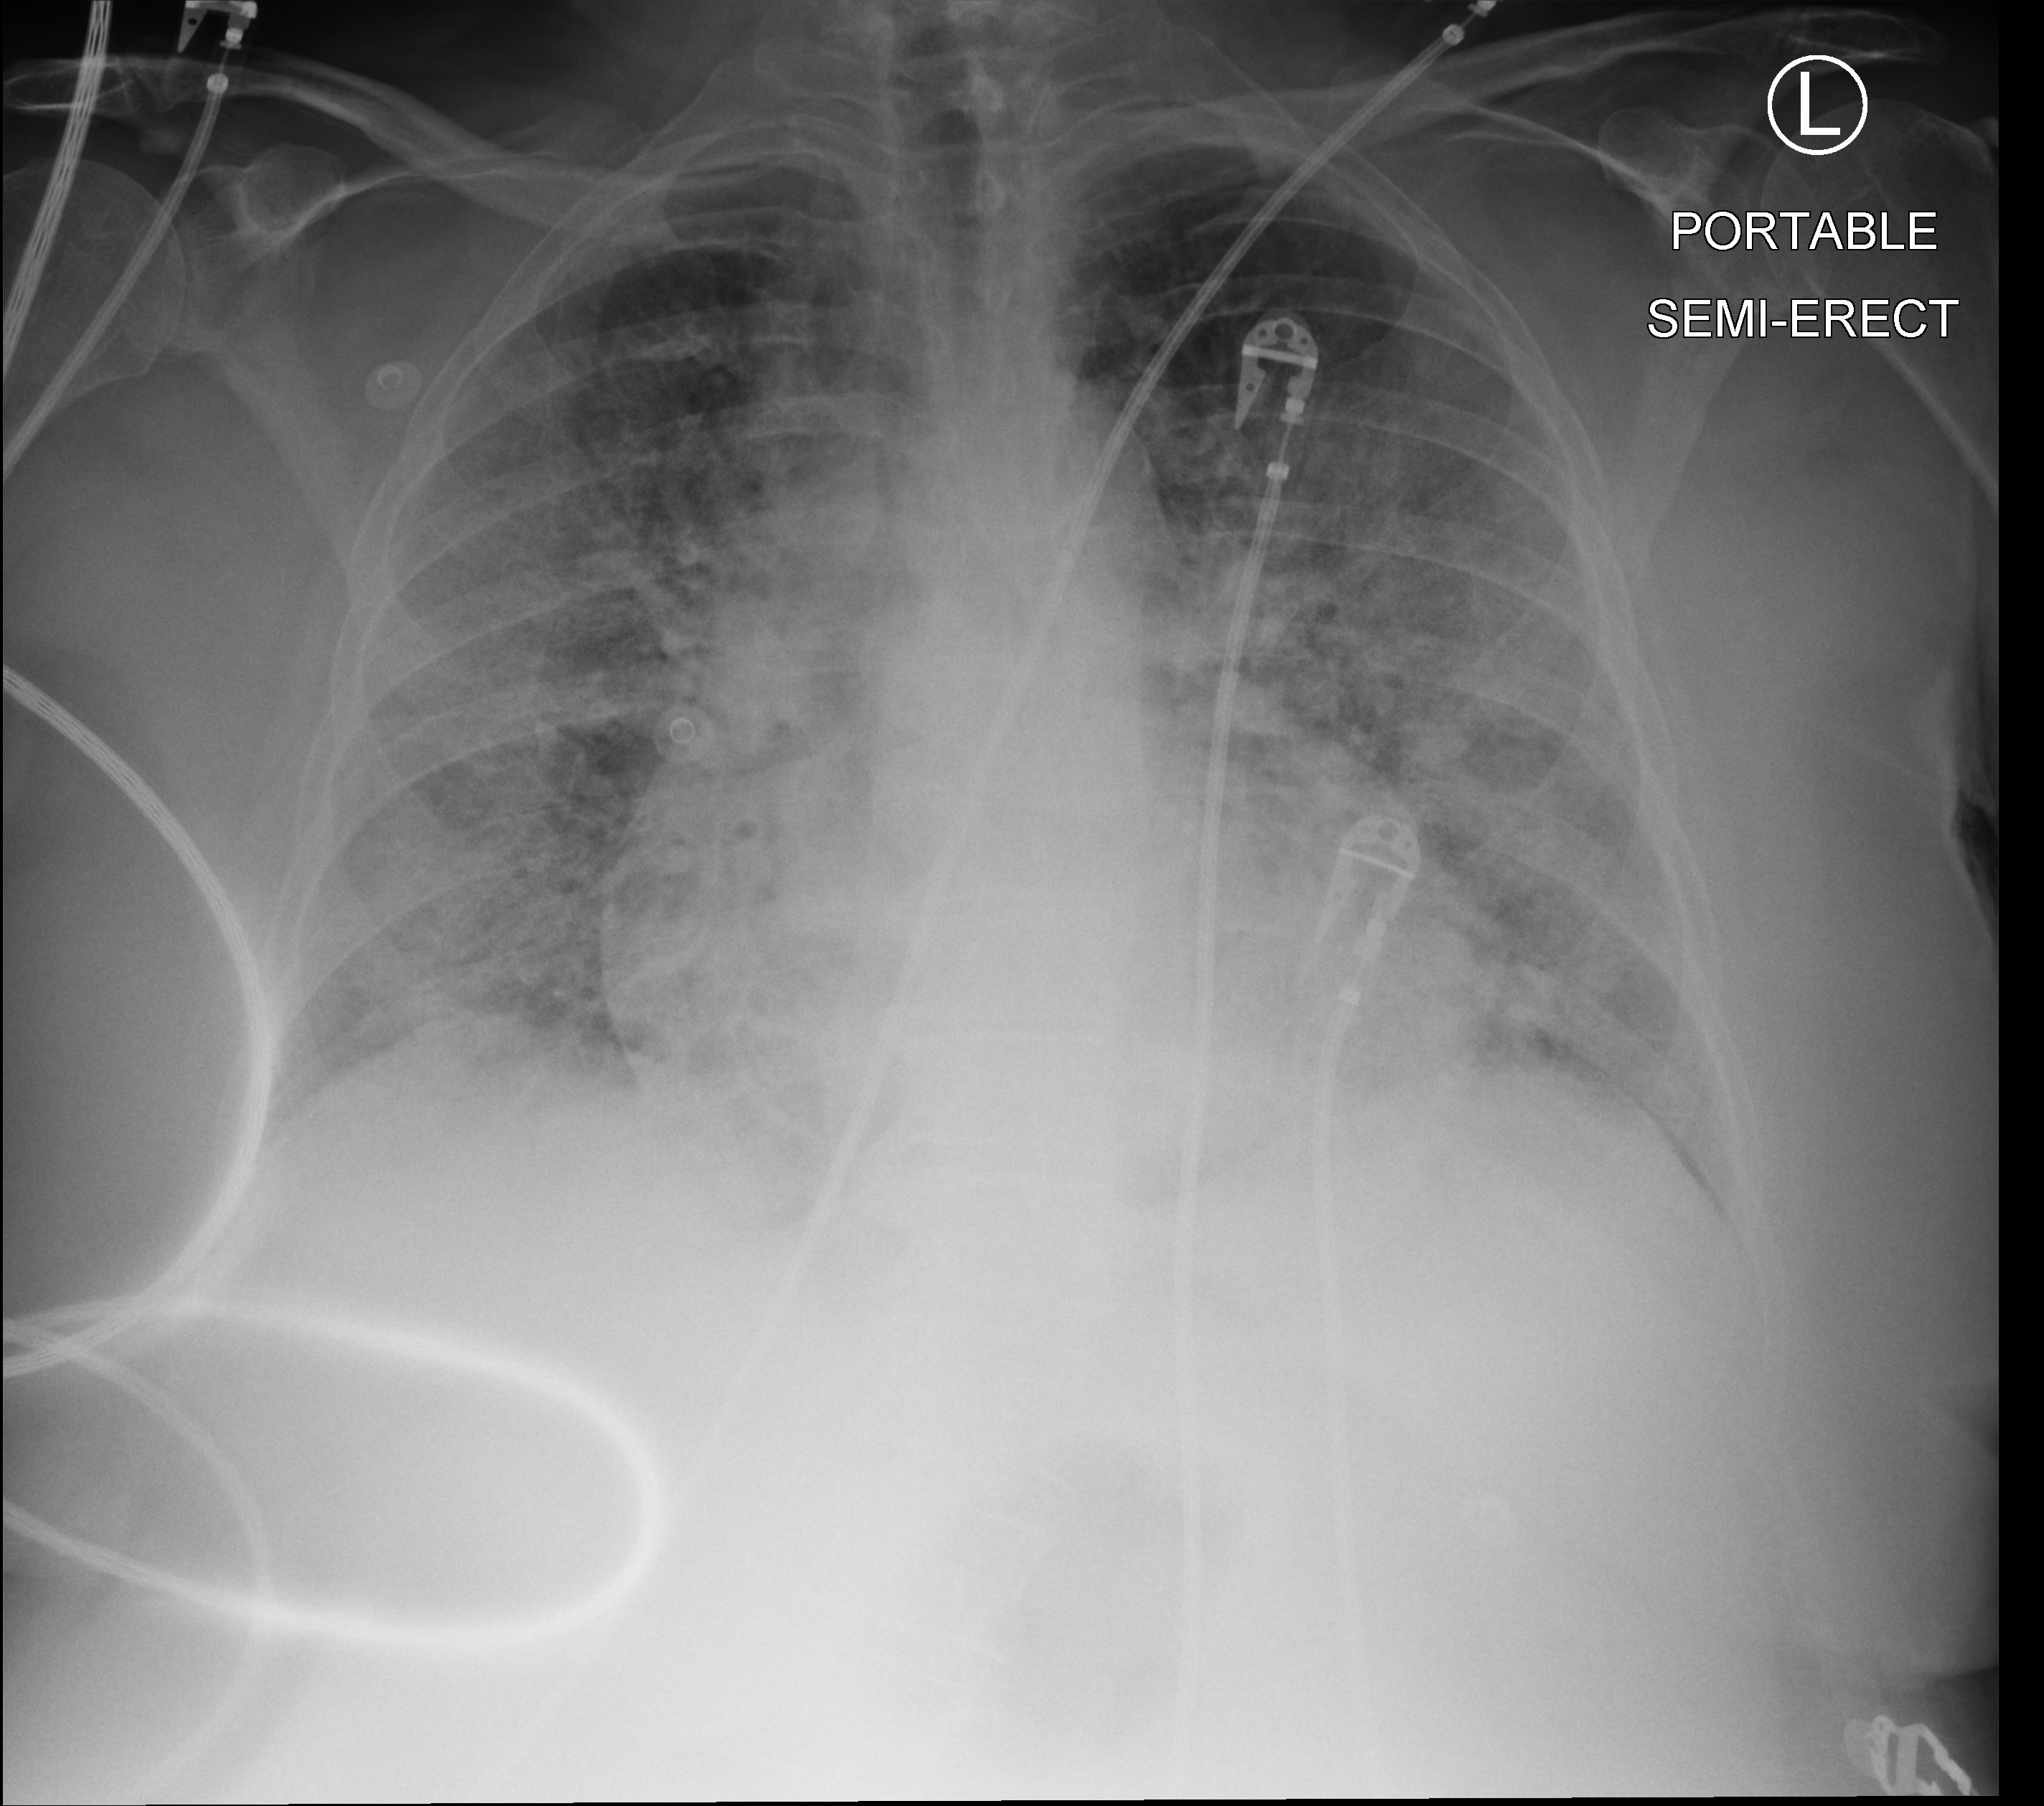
Frontal chest radiograph.
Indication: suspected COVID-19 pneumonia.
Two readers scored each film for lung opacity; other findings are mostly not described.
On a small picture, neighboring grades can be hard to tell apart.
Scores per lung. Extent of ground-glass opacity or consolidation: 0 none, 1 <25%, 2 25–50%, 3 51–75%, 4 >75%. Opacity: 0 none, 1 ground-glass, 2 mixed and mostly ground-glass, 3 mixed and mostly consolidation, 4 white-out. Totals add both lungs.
Reader 1: extent right 3, left 3 (total 6); opacity right 1, left 1 (total 2).
Reader 2: extent right 3, left 3 (total 6); opacity right 2, left 2 (total 4).